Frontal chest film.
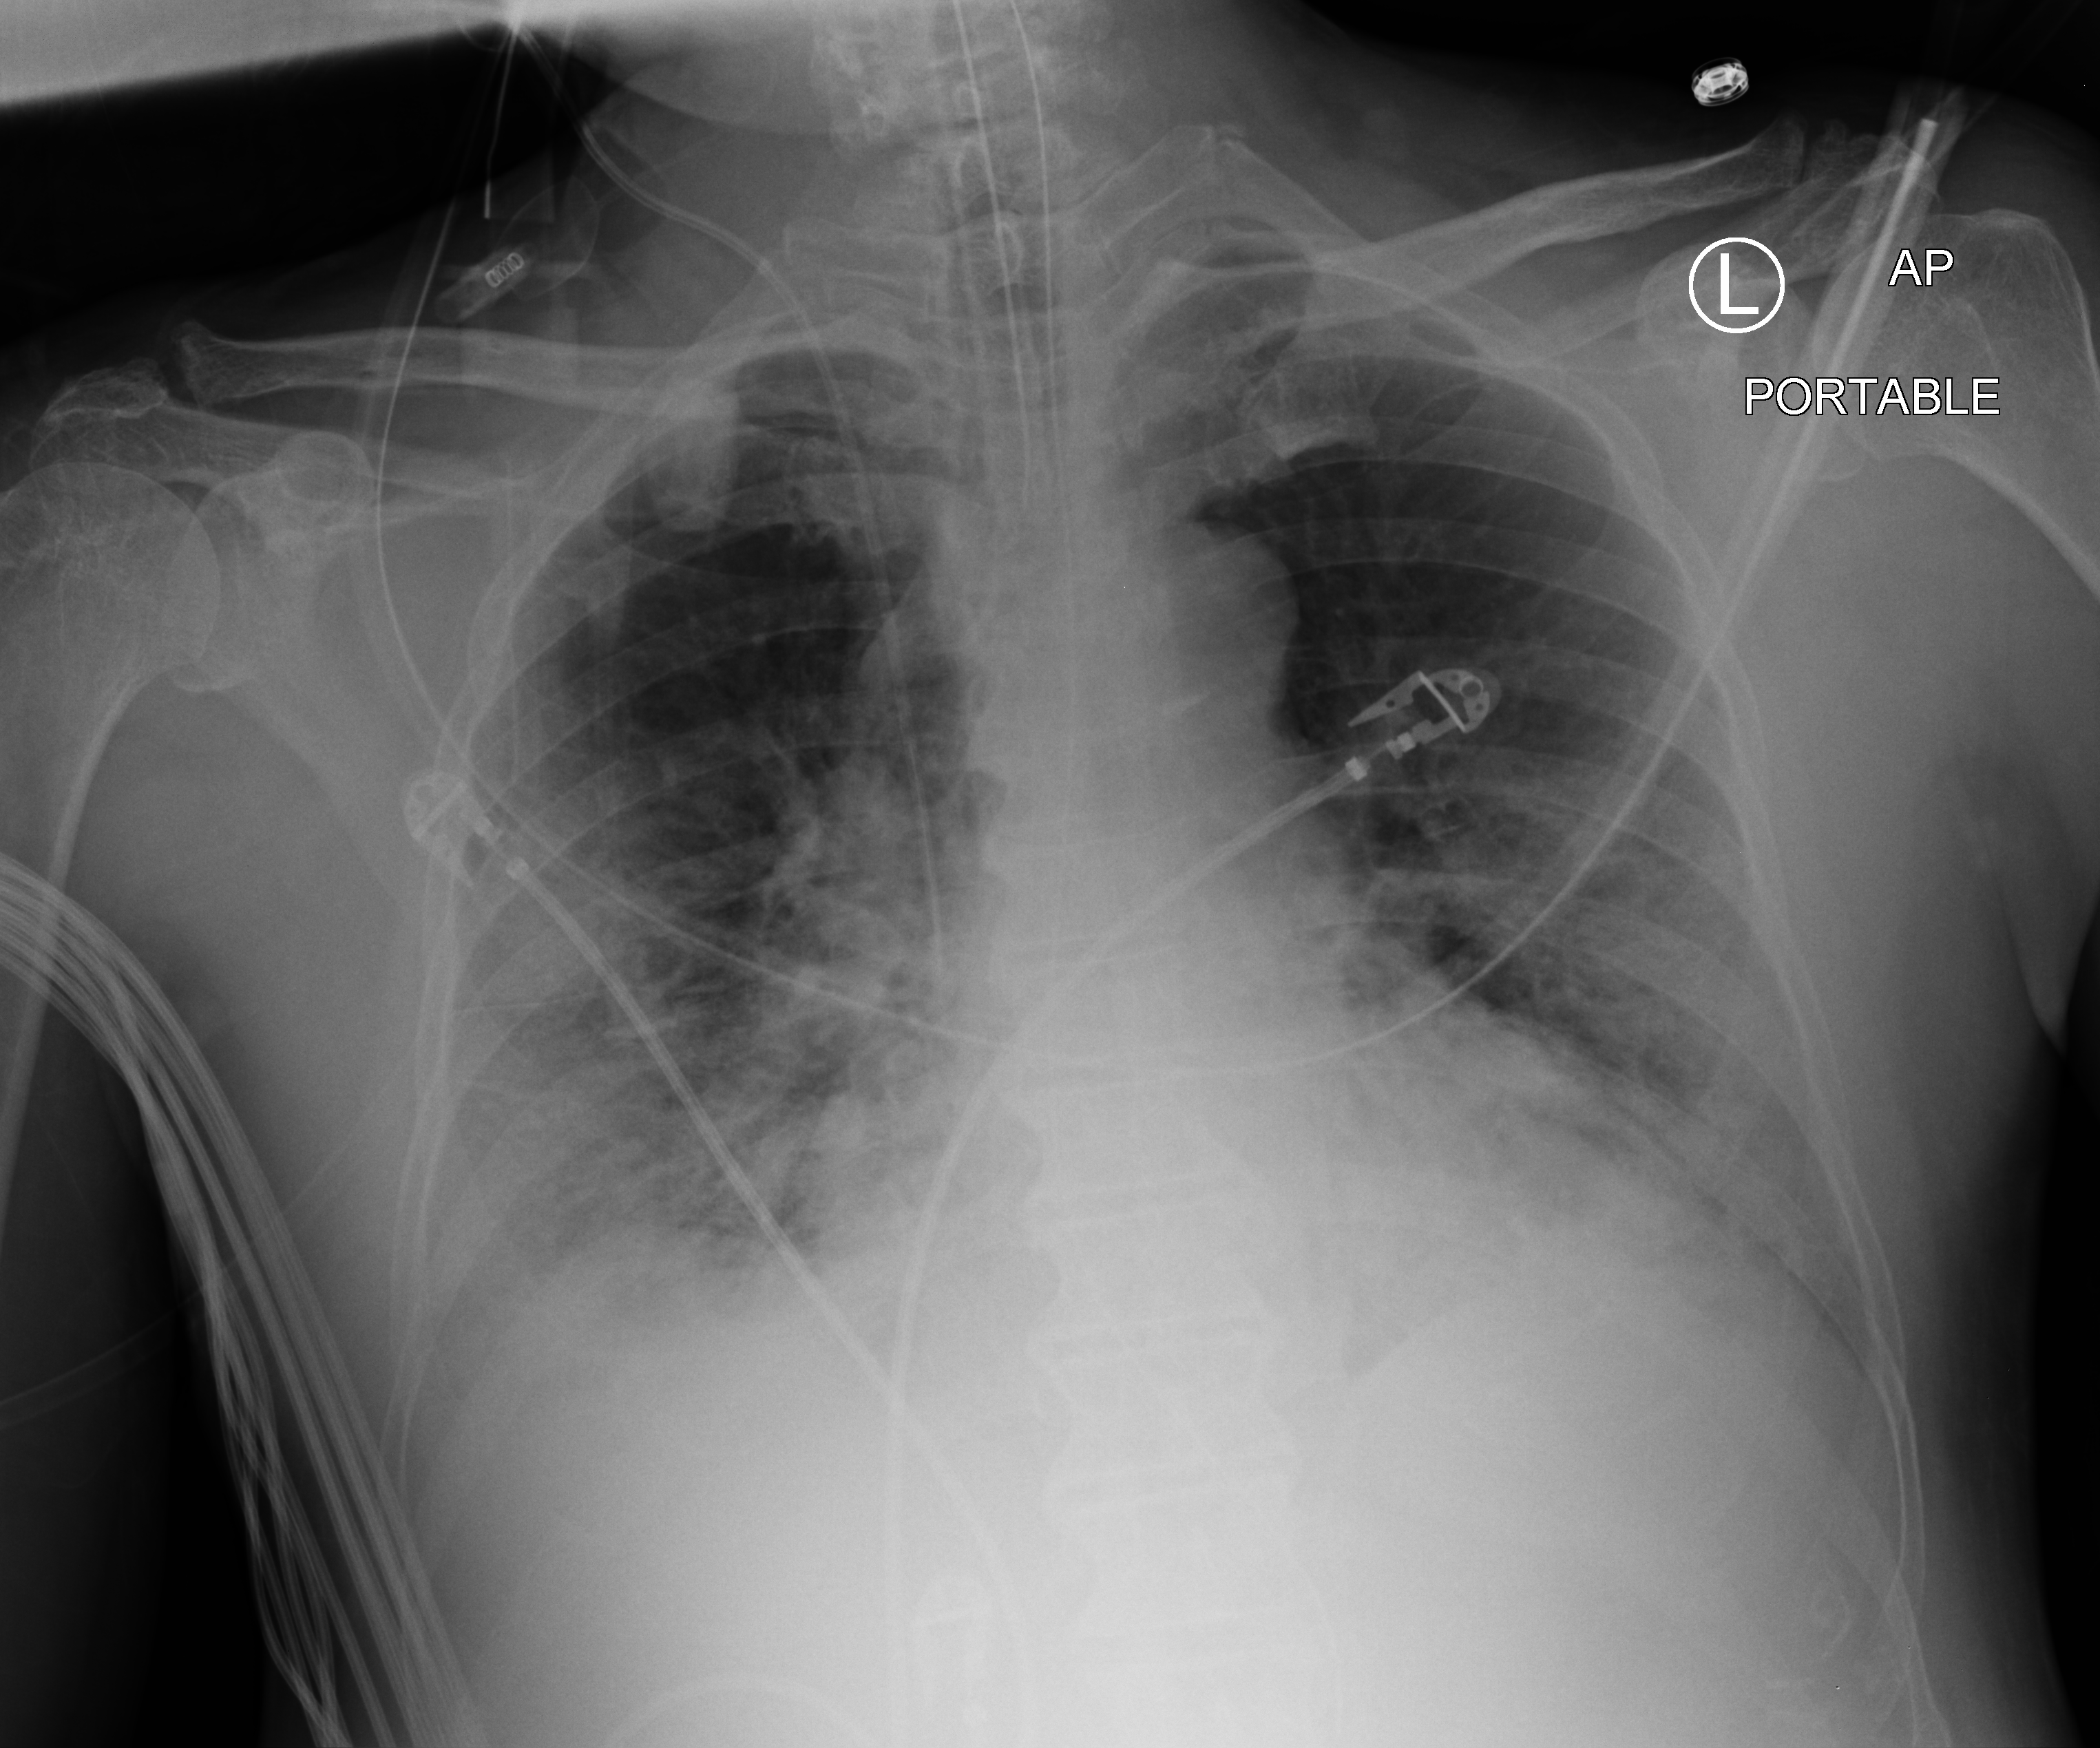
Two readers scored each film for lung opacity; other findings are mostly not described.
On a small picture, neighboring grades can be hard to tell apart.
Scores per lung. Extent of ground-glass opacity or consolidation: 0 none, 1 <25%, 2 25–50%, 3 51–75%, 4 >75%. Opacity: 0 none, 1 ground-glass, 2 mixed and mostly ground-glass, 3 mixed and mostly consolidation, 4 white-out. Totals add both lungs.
Reader 1: extent right 3, left 3 (total 6); opacity right 2, left 2 (total 4).
Reader 2: extent right 3, left 3 (total 6); opacity right 2, left 2 (total 4).